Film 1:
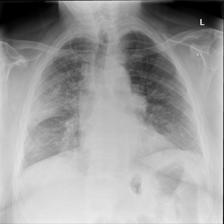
Chest X-ray, frontal view.
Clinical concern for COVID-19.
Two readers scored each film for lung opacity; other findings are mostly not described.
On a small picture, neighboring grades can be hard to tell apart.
Right lung: one reader saw mixed opacity, mostly consolidation, involving 51–75%; the other saw mixed opacity, mostly ground-glass, involving 51–75%. Left lung: ground-glass opacity, involving up to 50% (readers differ).
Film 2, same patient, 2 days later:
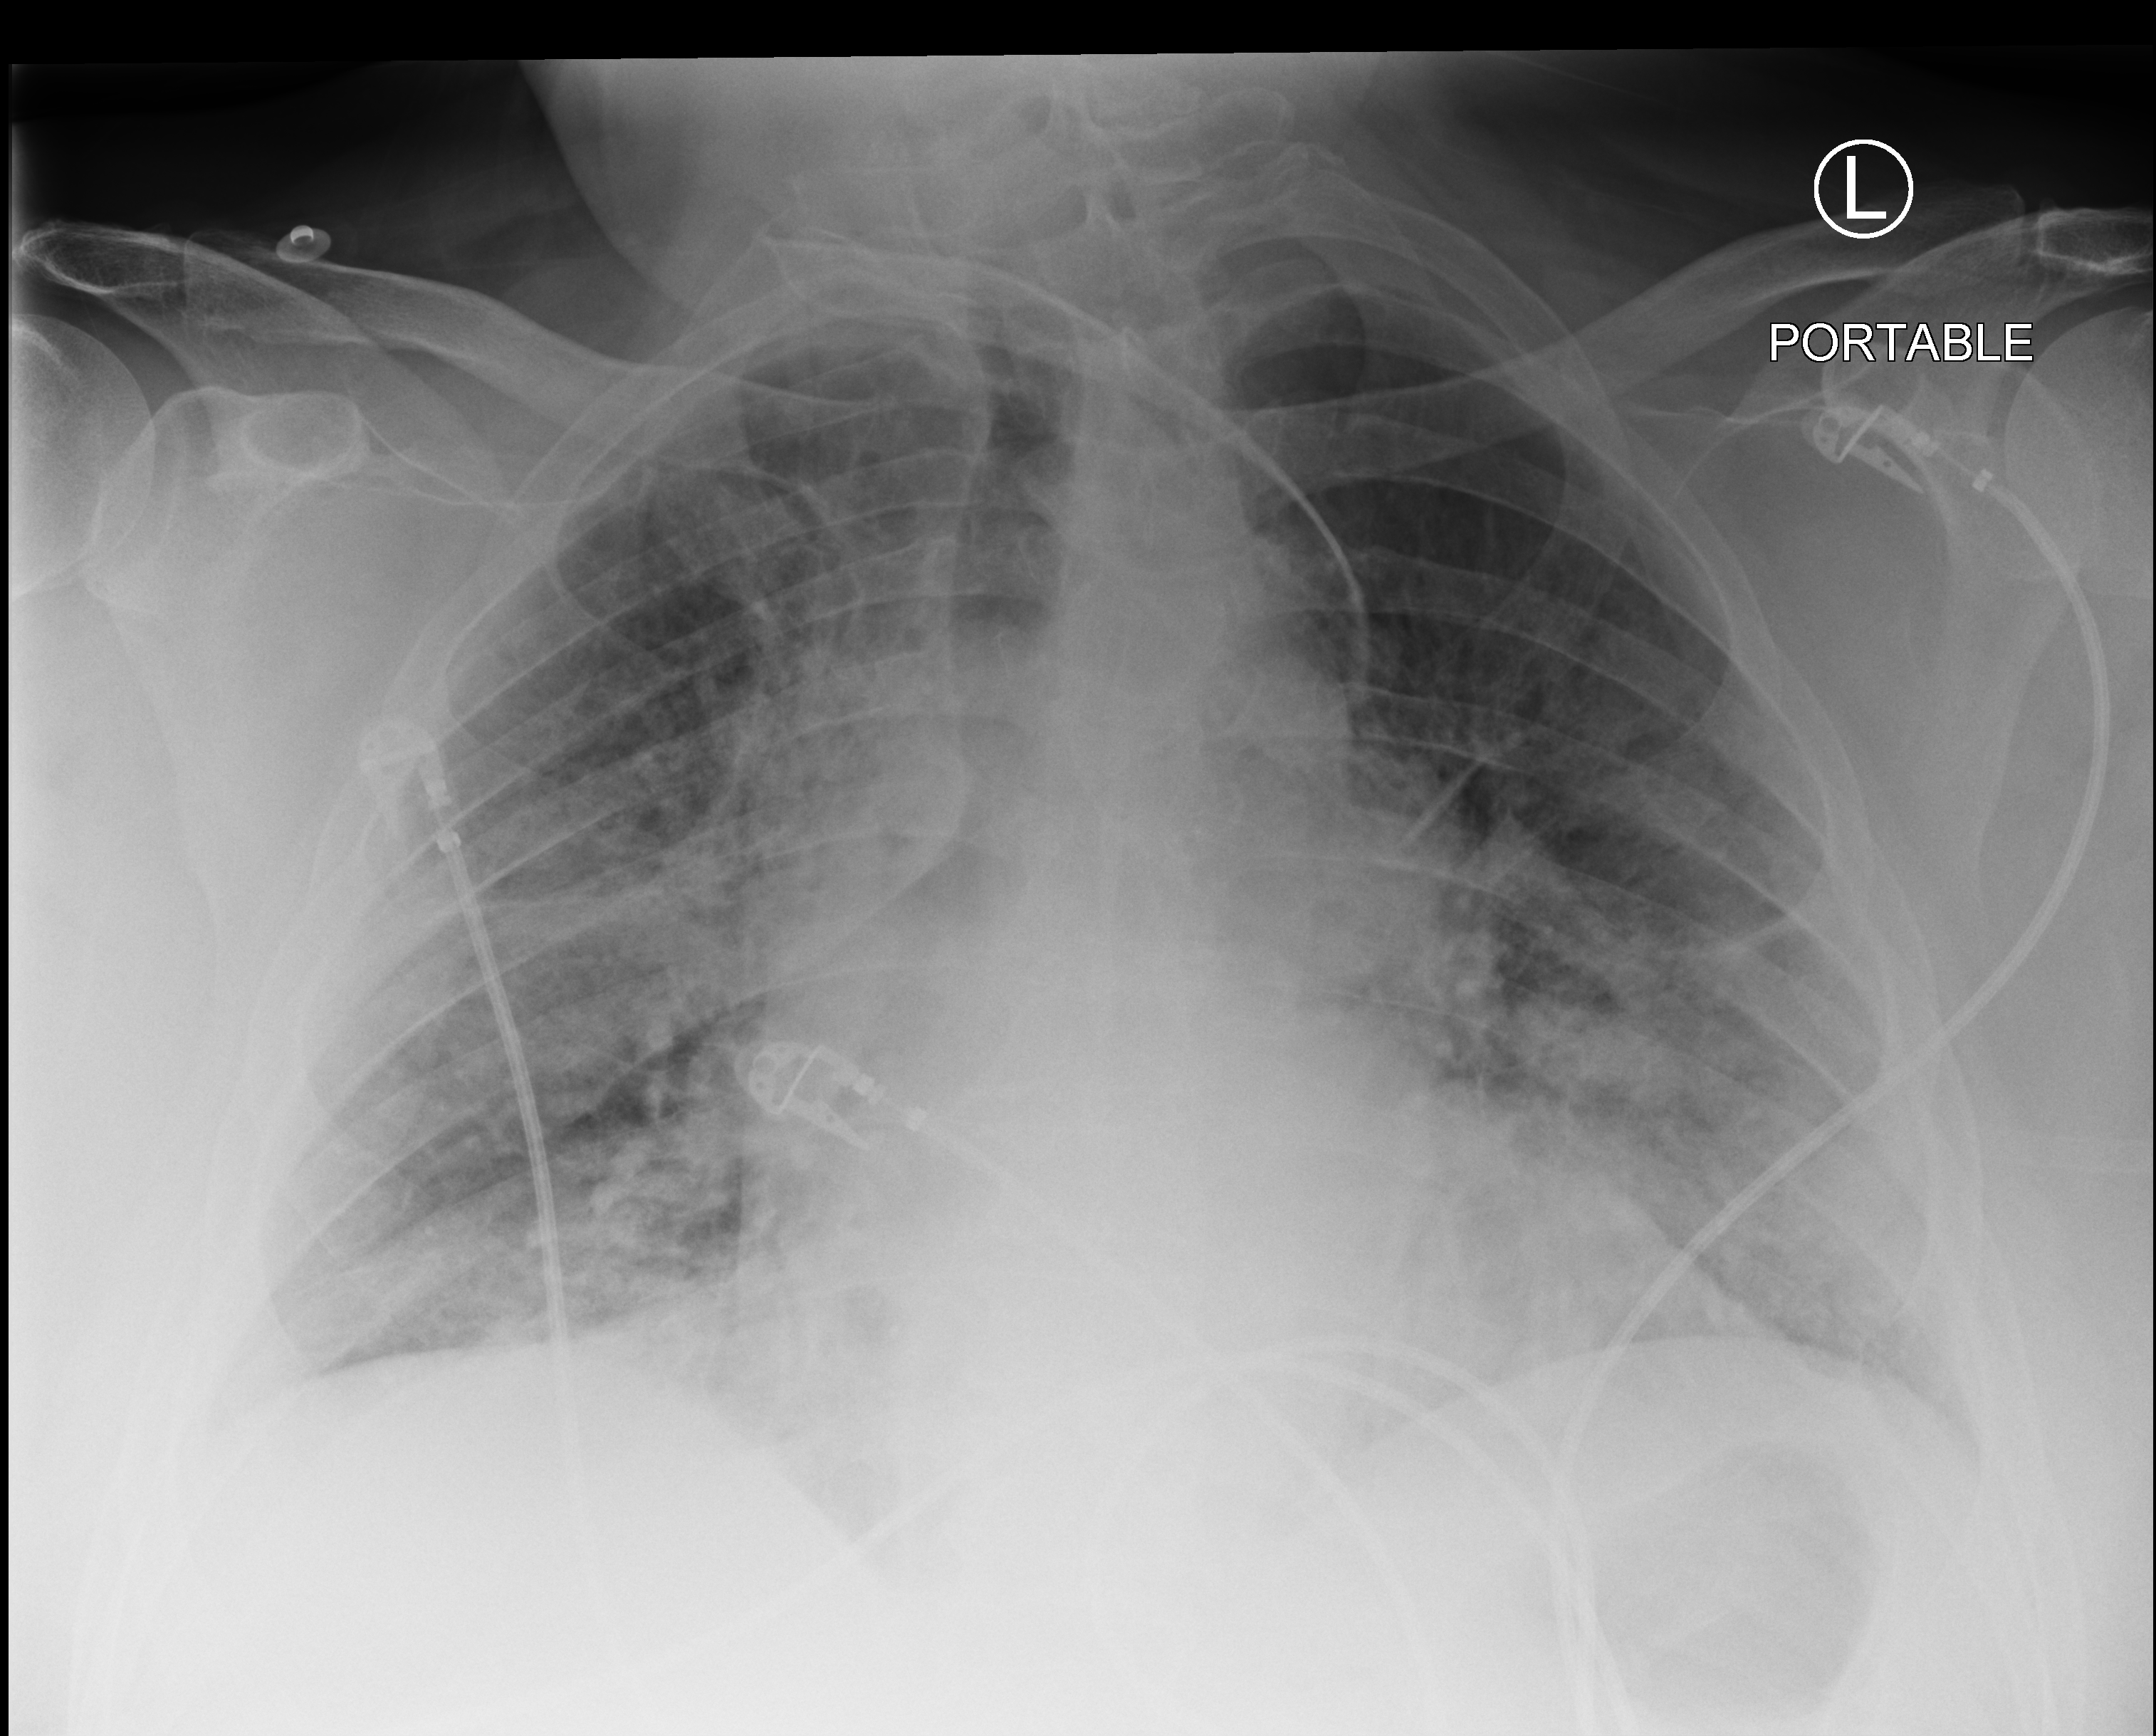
Right lung: one reader saw mixed opacity, mostly consolidation, involving 51–75%; the other saw mixed opacity, mostly ground-glass, involving over 75%. Left lung: one reader saw mixed opacity, mostly consolidation, involving 25–50%; the other saw mixed opacity, mostly ground-glass, involving 25–50%.
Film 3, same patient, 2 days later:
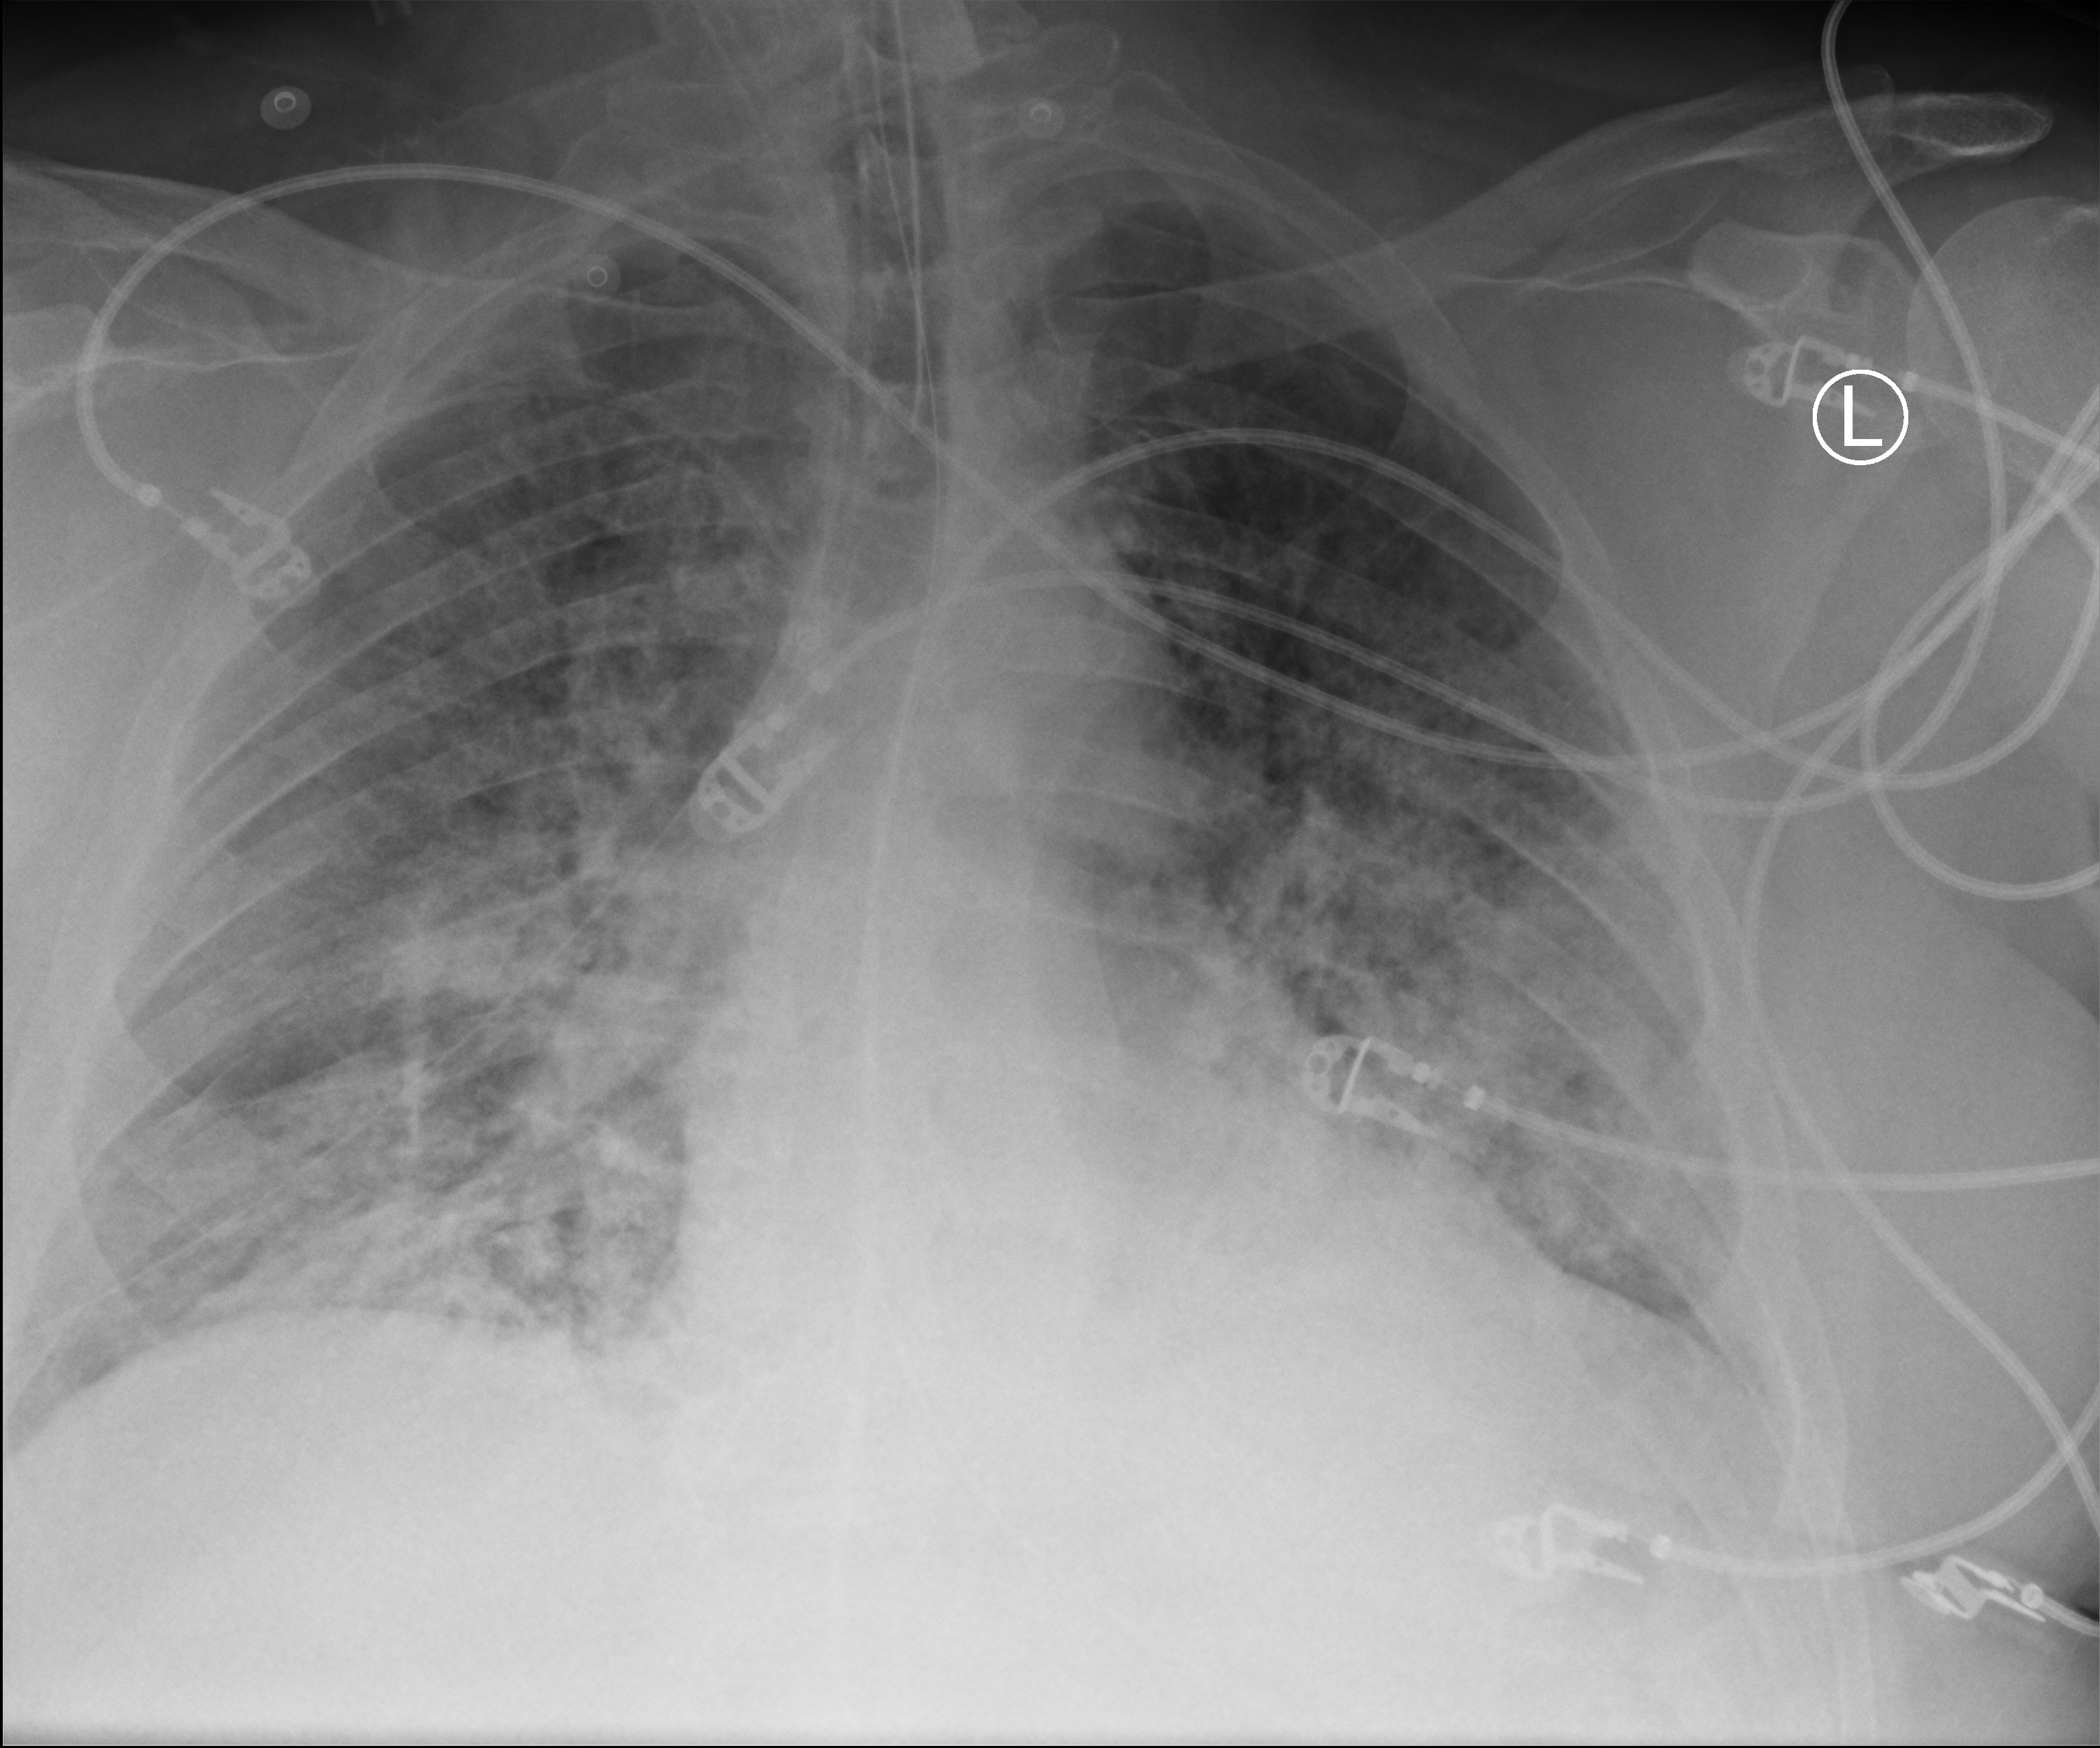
Right lung: one reader saw mixed opacity, mostly consolidation, involving over 75%; the other saw mixed opacity, mostly ground-glass, involving over 75%. Left lung: one reader saw mixed opacity, mostly consolidation, involving 51–75%; the other saw mixed opacity, mostly ground-glass, involving 51–75%.
Mean total extent rose from 4.5 of 8 on the first film to 7 on the last.